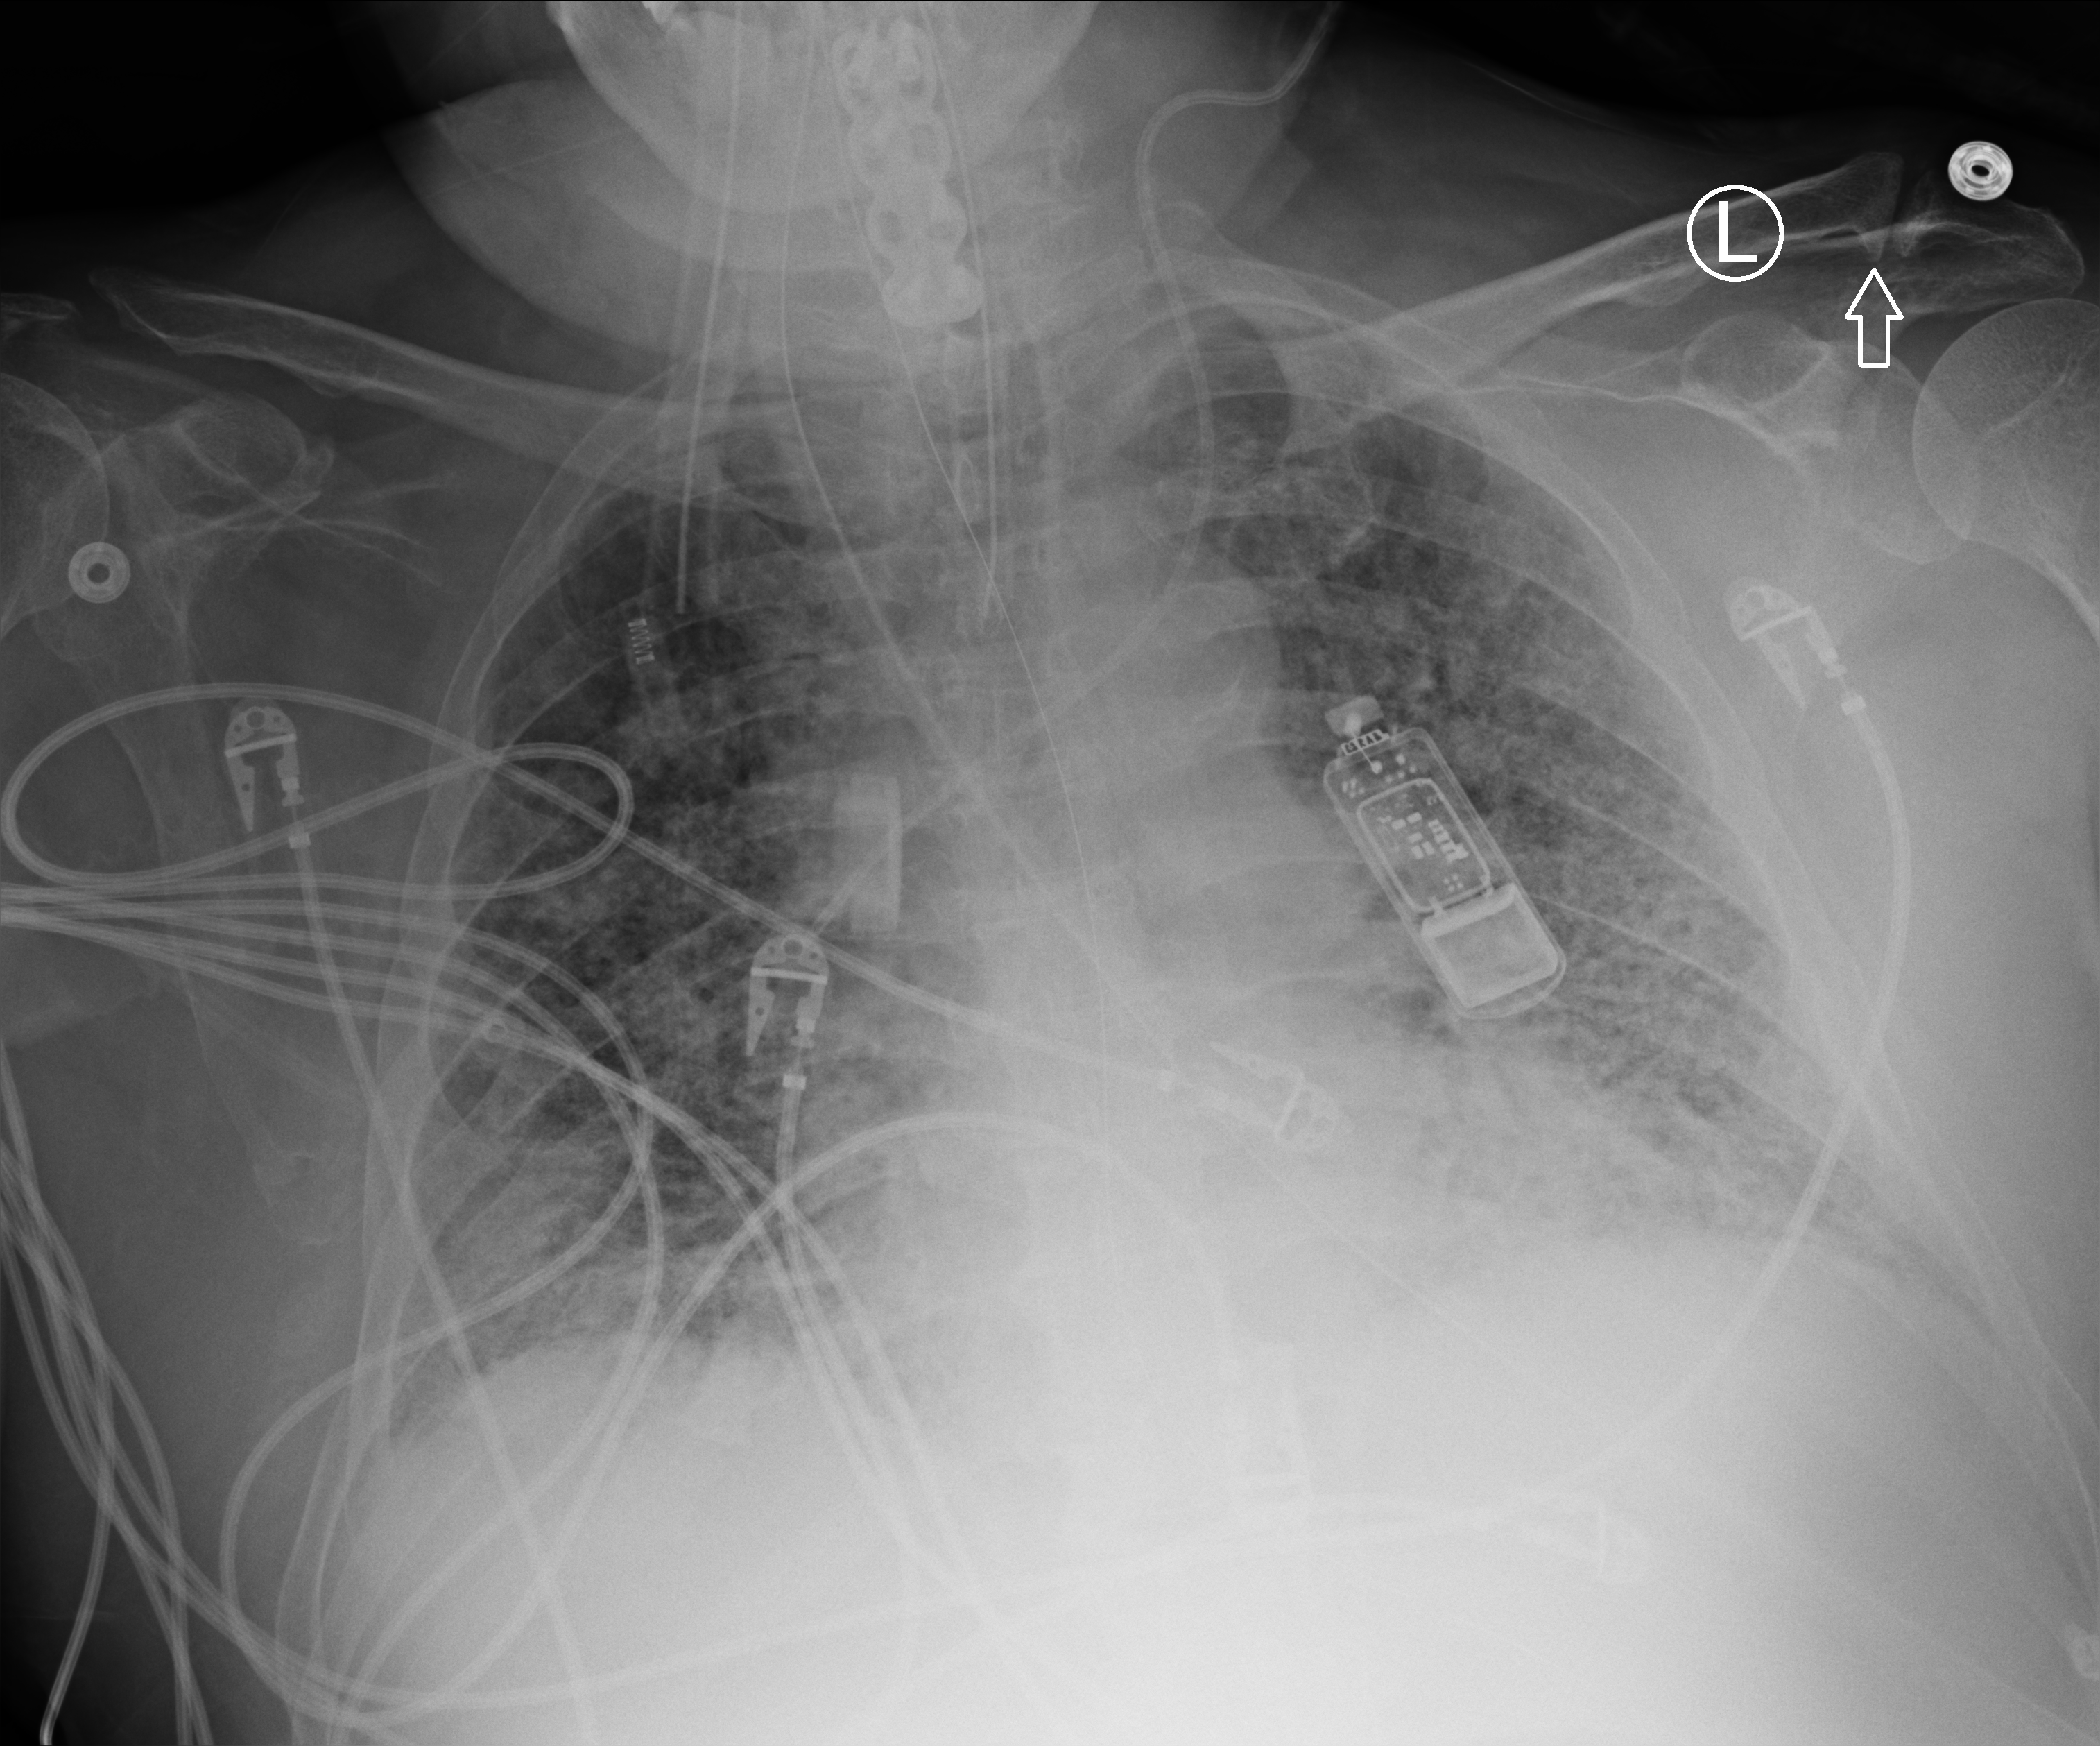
Frontal chest film.
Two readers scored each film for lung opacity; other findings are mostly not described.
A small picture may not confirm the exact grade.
Right lung: ground-glass opacity, involving over 75%. Left lung: ground-glass opacity, involving over 75%.